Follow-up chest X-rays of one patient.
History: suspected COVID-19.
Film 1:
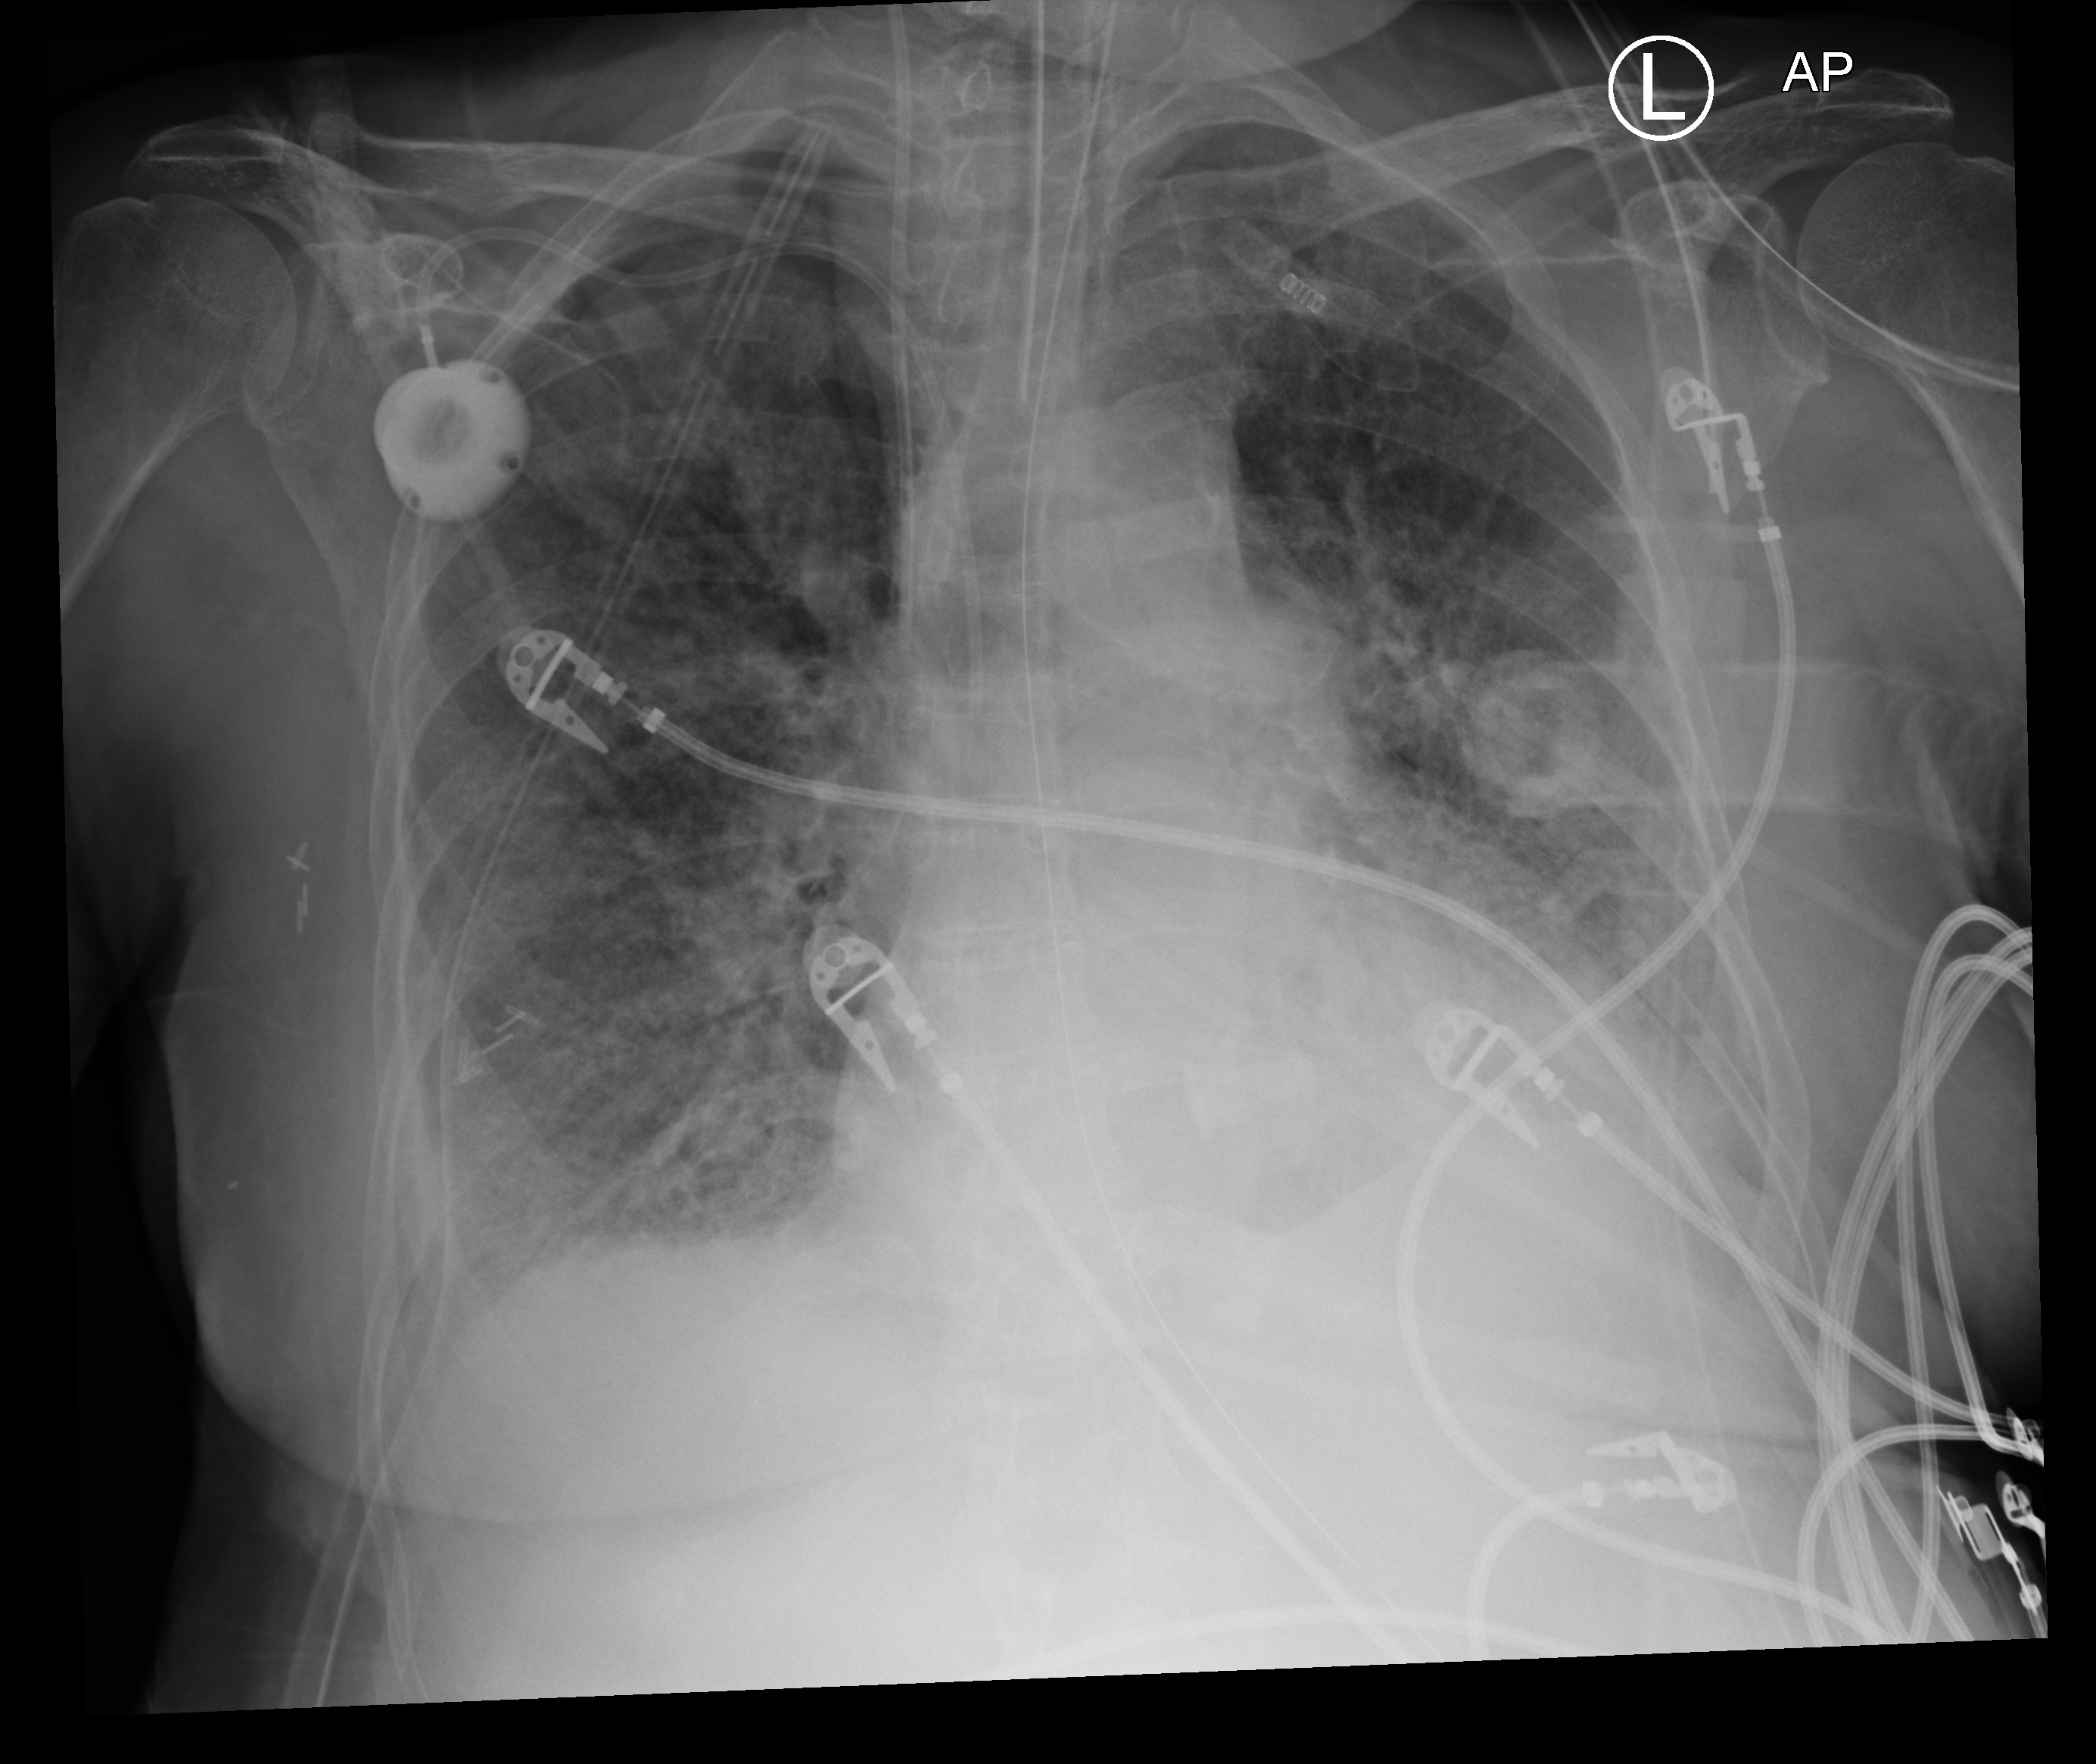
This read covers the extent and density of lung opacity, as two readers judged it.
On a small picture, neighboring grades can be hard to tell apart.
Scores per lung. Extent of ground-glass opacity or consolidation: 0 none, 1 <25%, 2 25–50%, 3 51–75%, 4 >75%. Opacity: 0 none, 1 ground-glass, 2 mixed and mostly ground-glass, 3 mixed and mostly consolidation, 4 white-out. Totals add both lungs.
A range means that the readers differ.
Right lung extent 3–4, opacity 2; left lung extent 3–4, opacity 3. Mean totals: extent 7 of 8, opacity 5 of 8.
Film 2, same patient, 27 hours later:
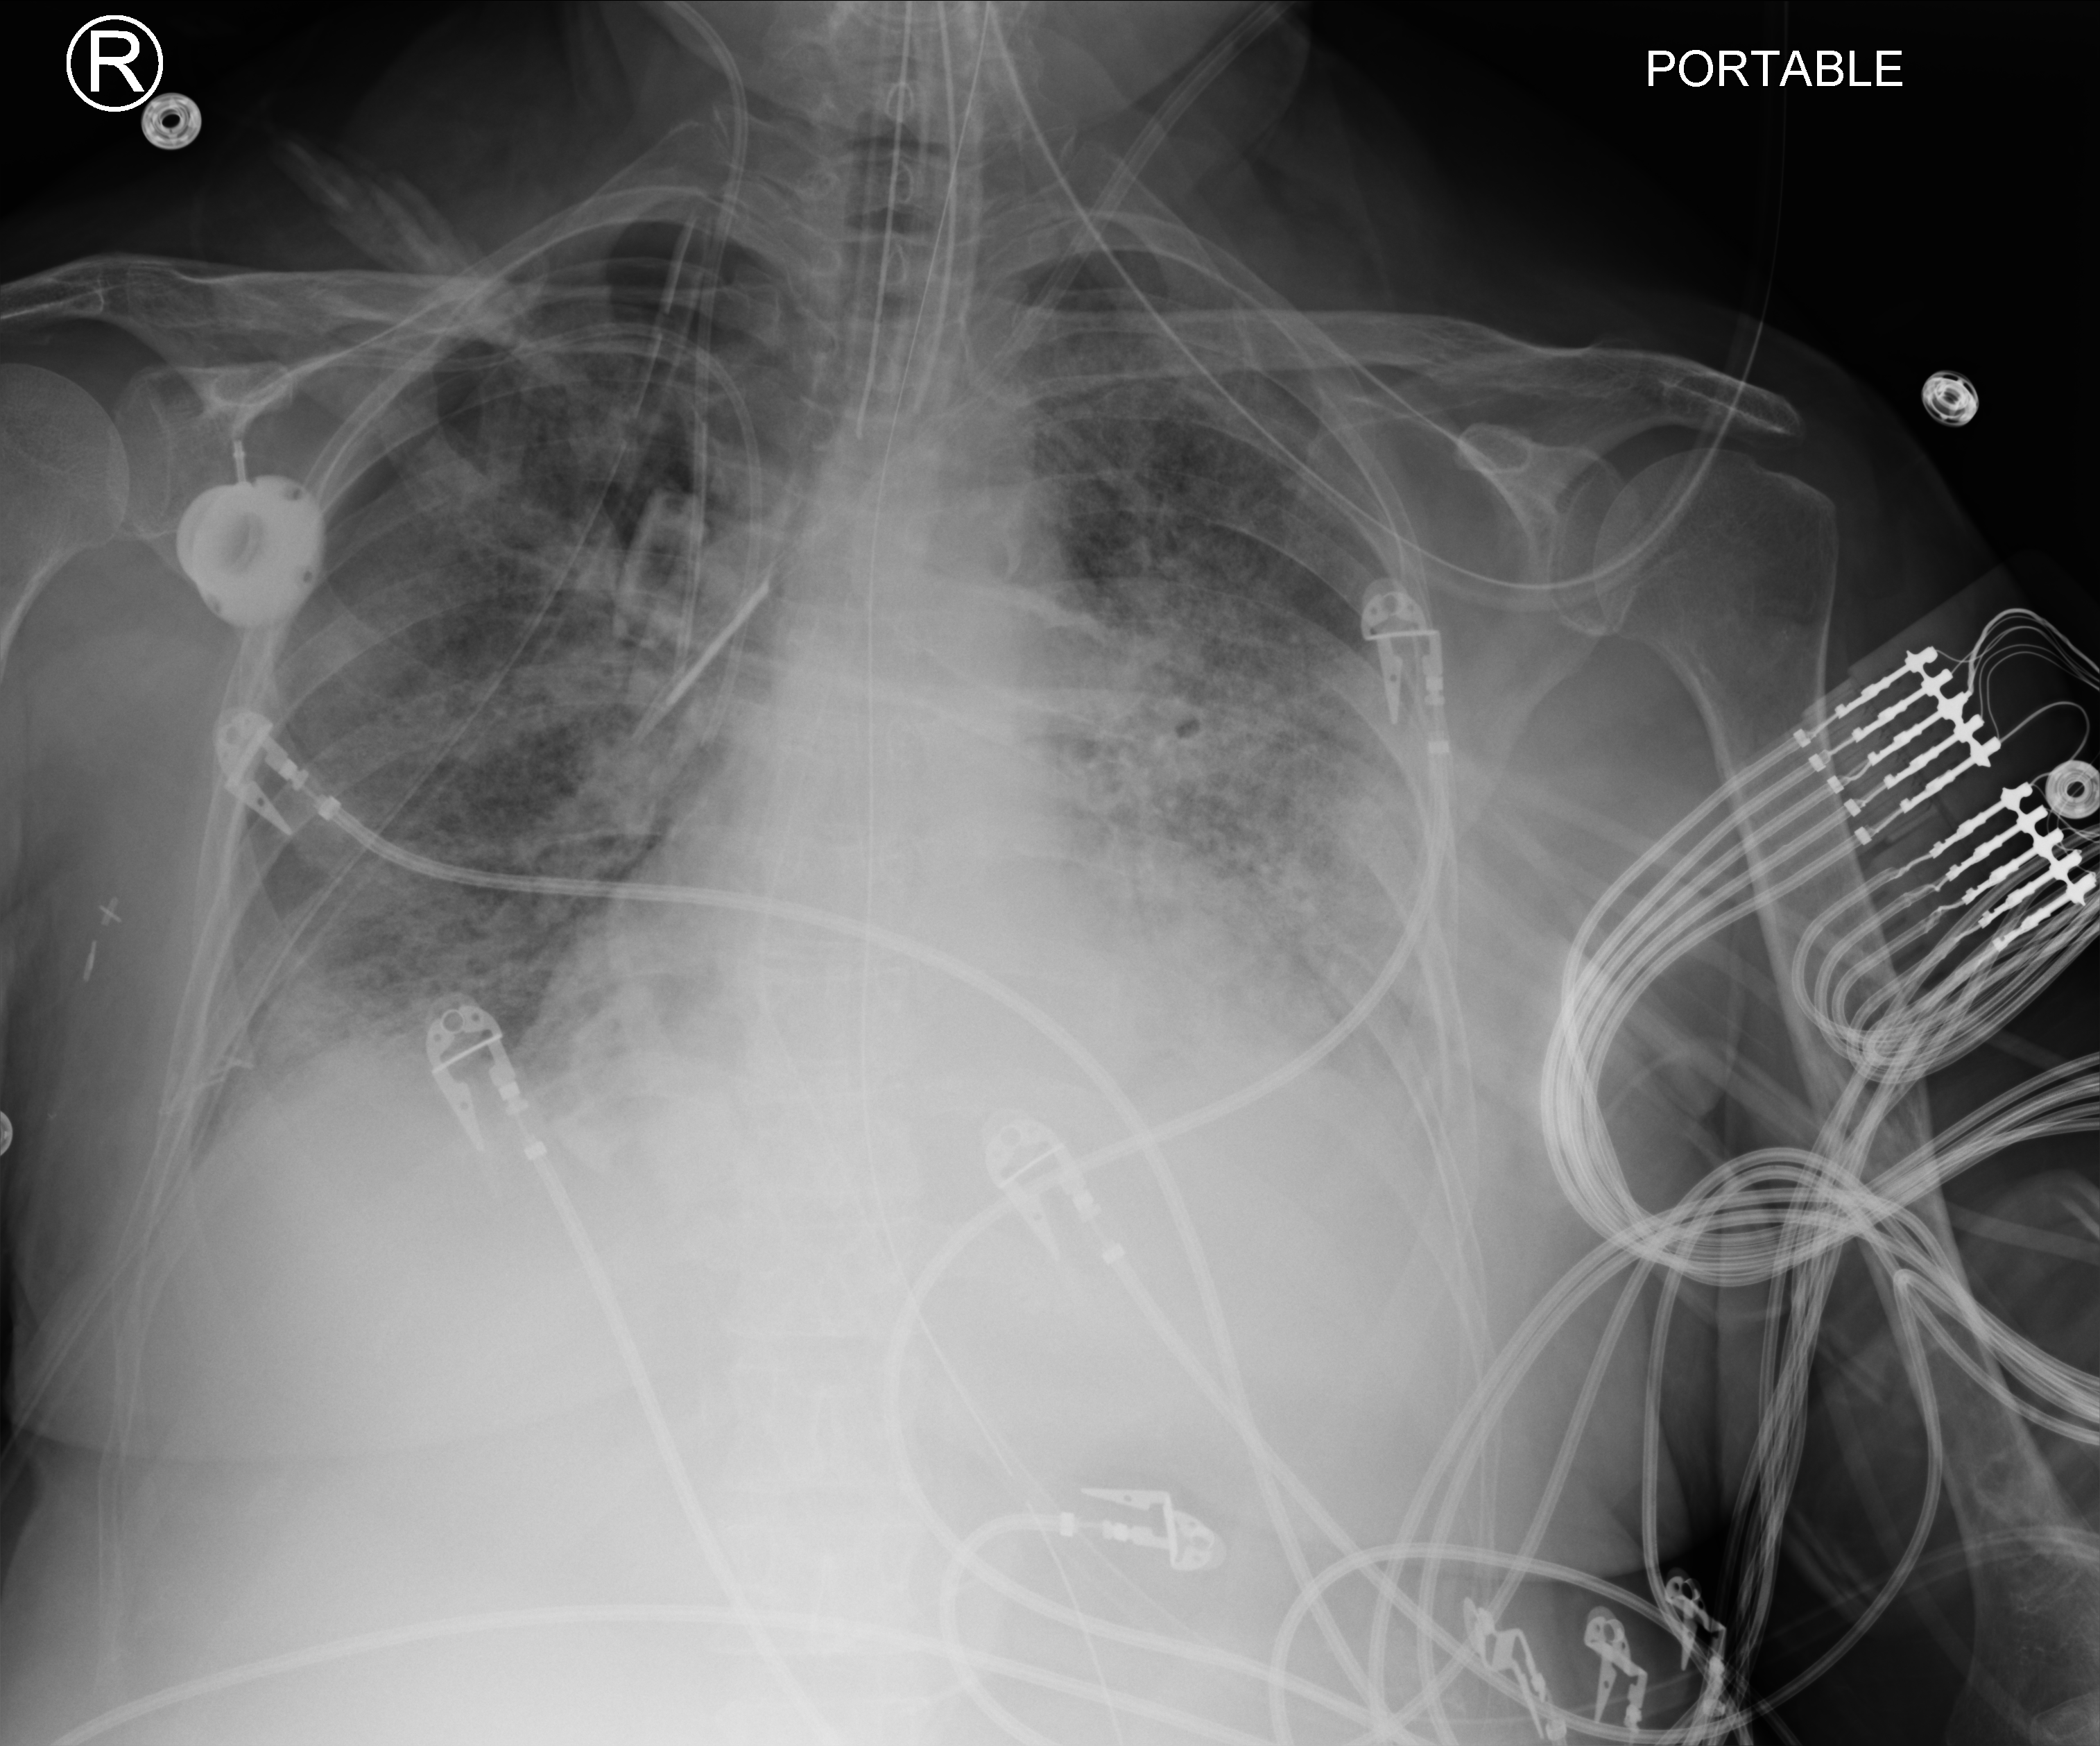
Right lung extent 4, opacity 2–3; left lung extent 4, opacity 3. Mean totals: extent 8 of 8, opacity 5.5 of 8.
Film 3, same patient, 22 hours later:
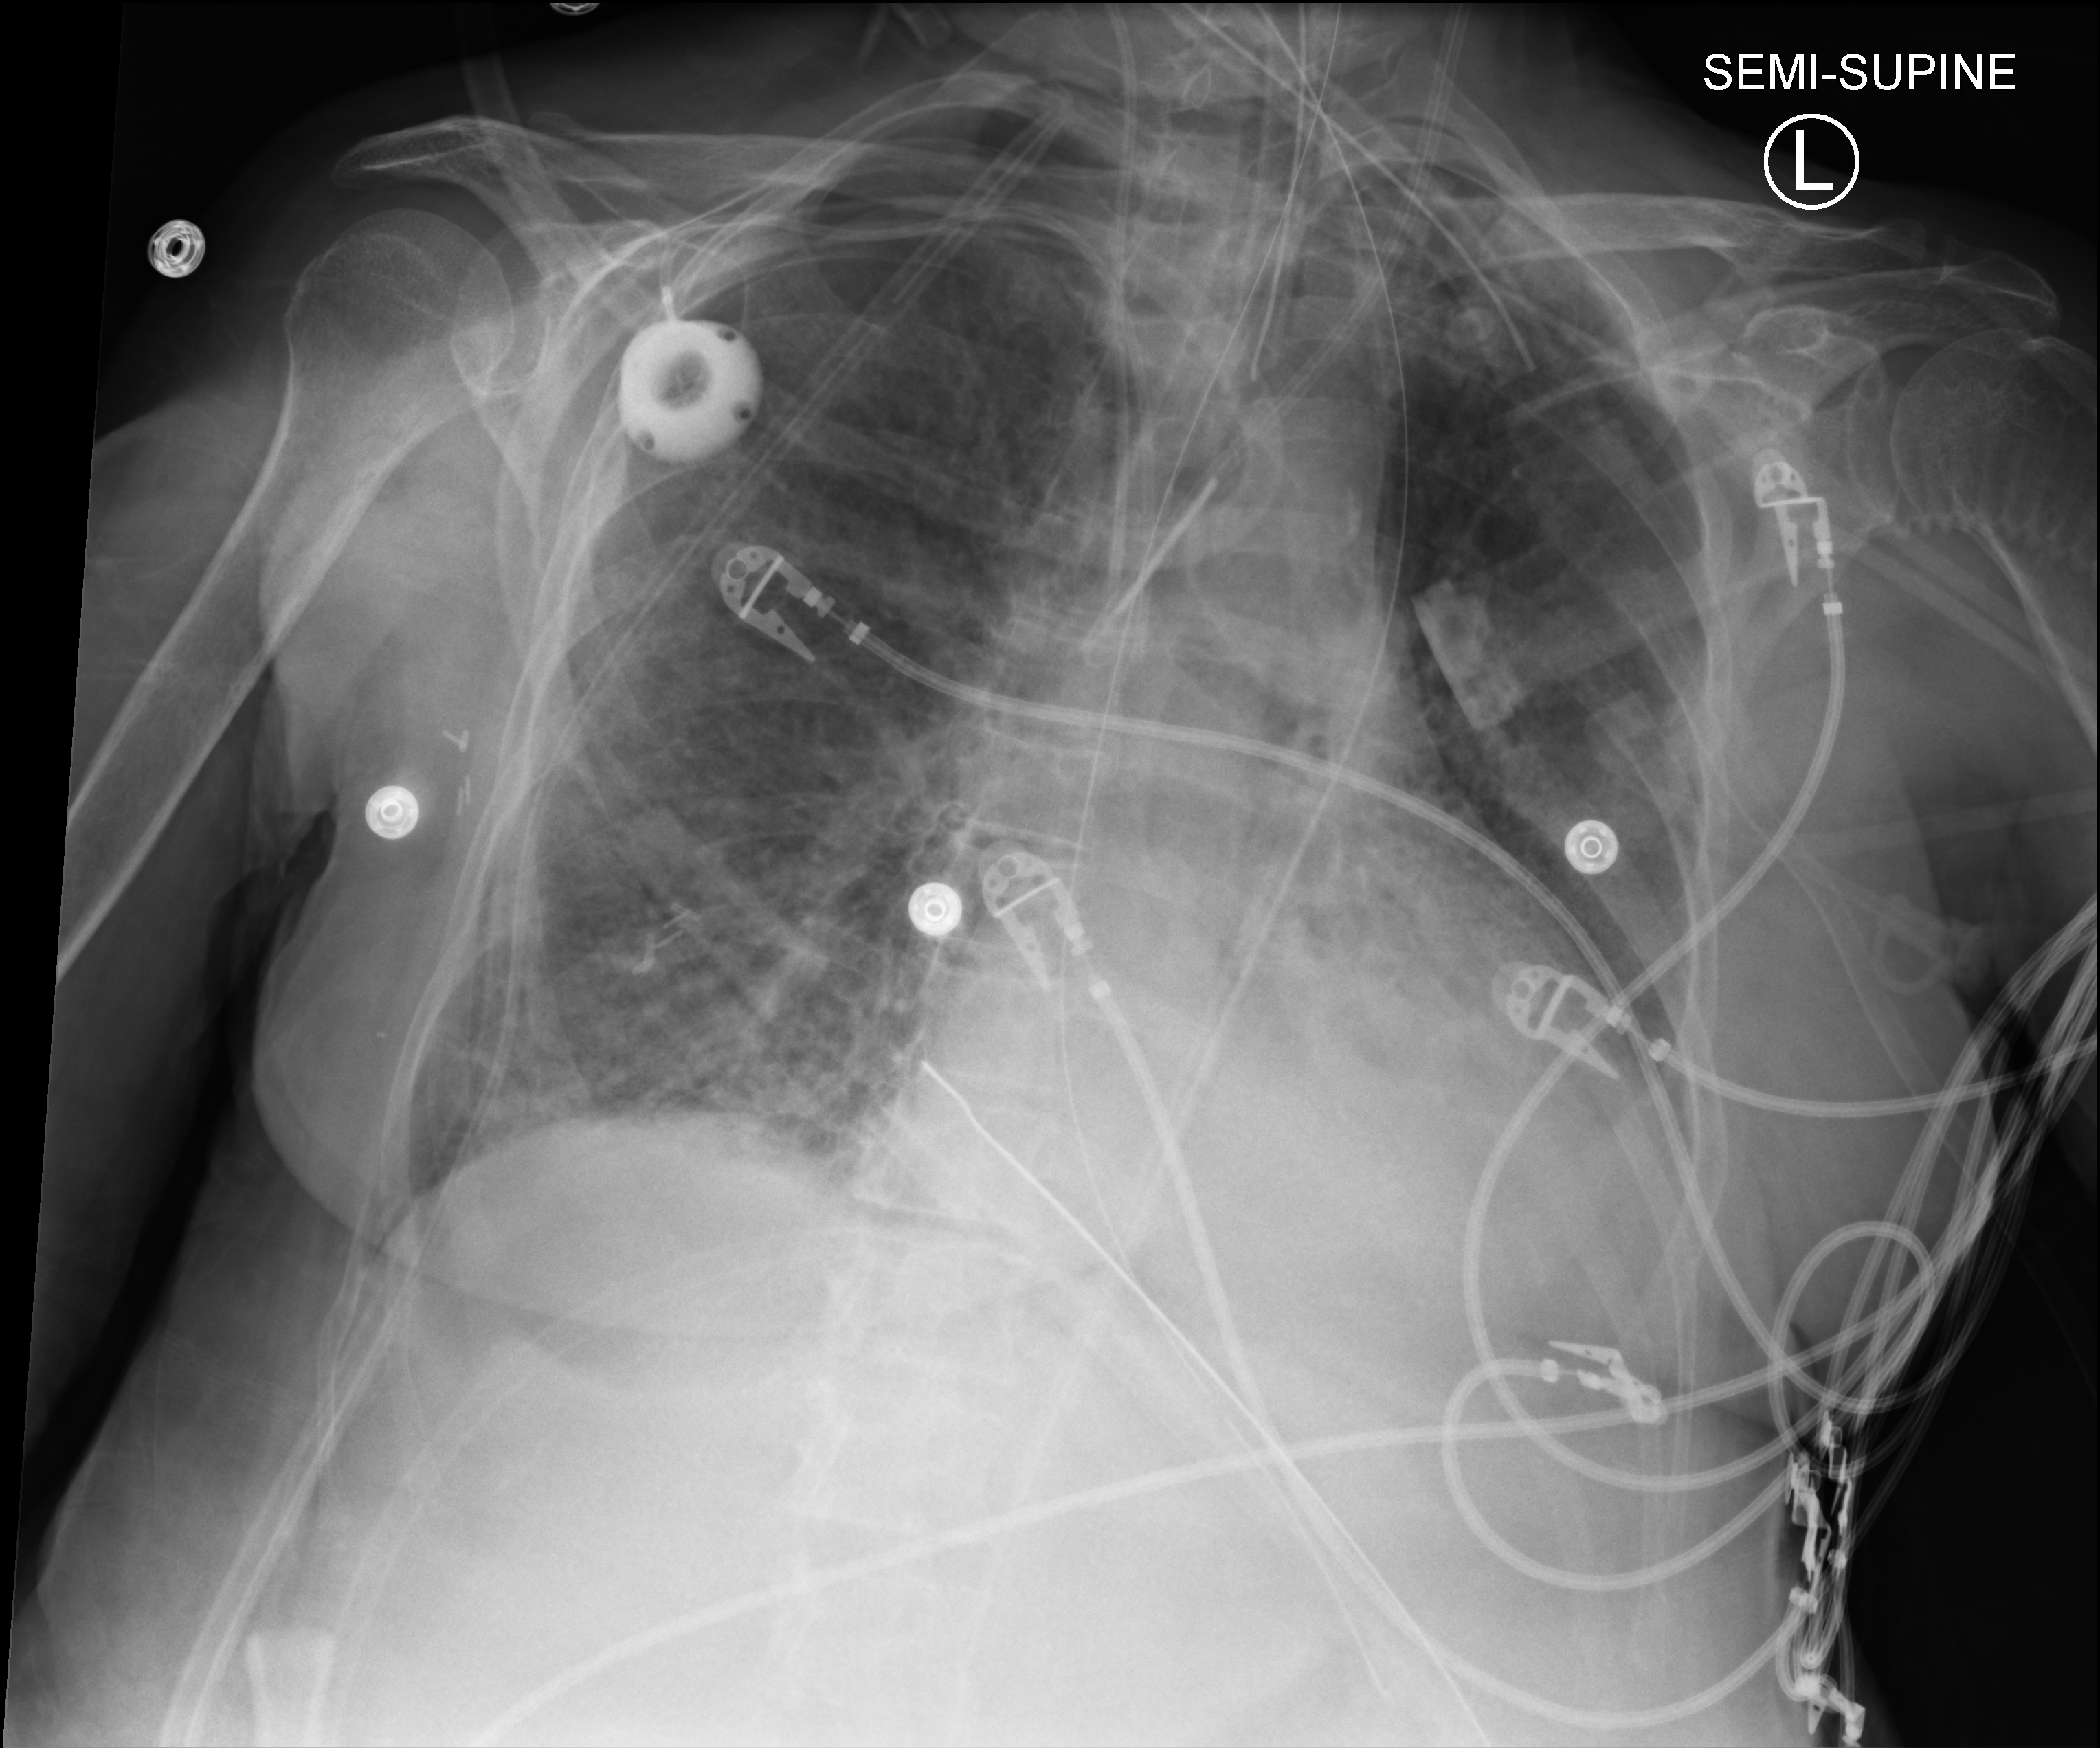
Right lung extent 1–3, opacity 2; left lung extent 2, opacity 2–3. Mean totals: extent 4 of 8, opacity 4.5 of 8.
From the first film to the last, mean total extent fell from 7 to 4 of 8.